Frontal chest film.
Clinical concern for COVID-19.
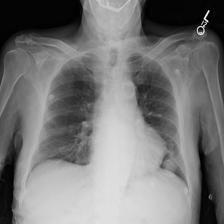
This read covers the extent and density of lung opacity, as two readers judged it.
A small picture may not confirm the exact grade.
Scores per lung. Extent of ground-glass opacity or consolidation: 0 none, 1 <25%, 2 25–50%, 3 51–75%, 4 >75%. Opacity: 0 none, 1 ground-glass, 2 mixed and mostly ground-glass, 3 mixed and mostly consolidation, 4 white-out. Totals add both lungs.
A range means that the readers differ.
Right lung extent 0, opacity 0; left lung extent 1, opacity 2–3. Mean totals: extent 1 of 8, opacity 2.5 of 8.